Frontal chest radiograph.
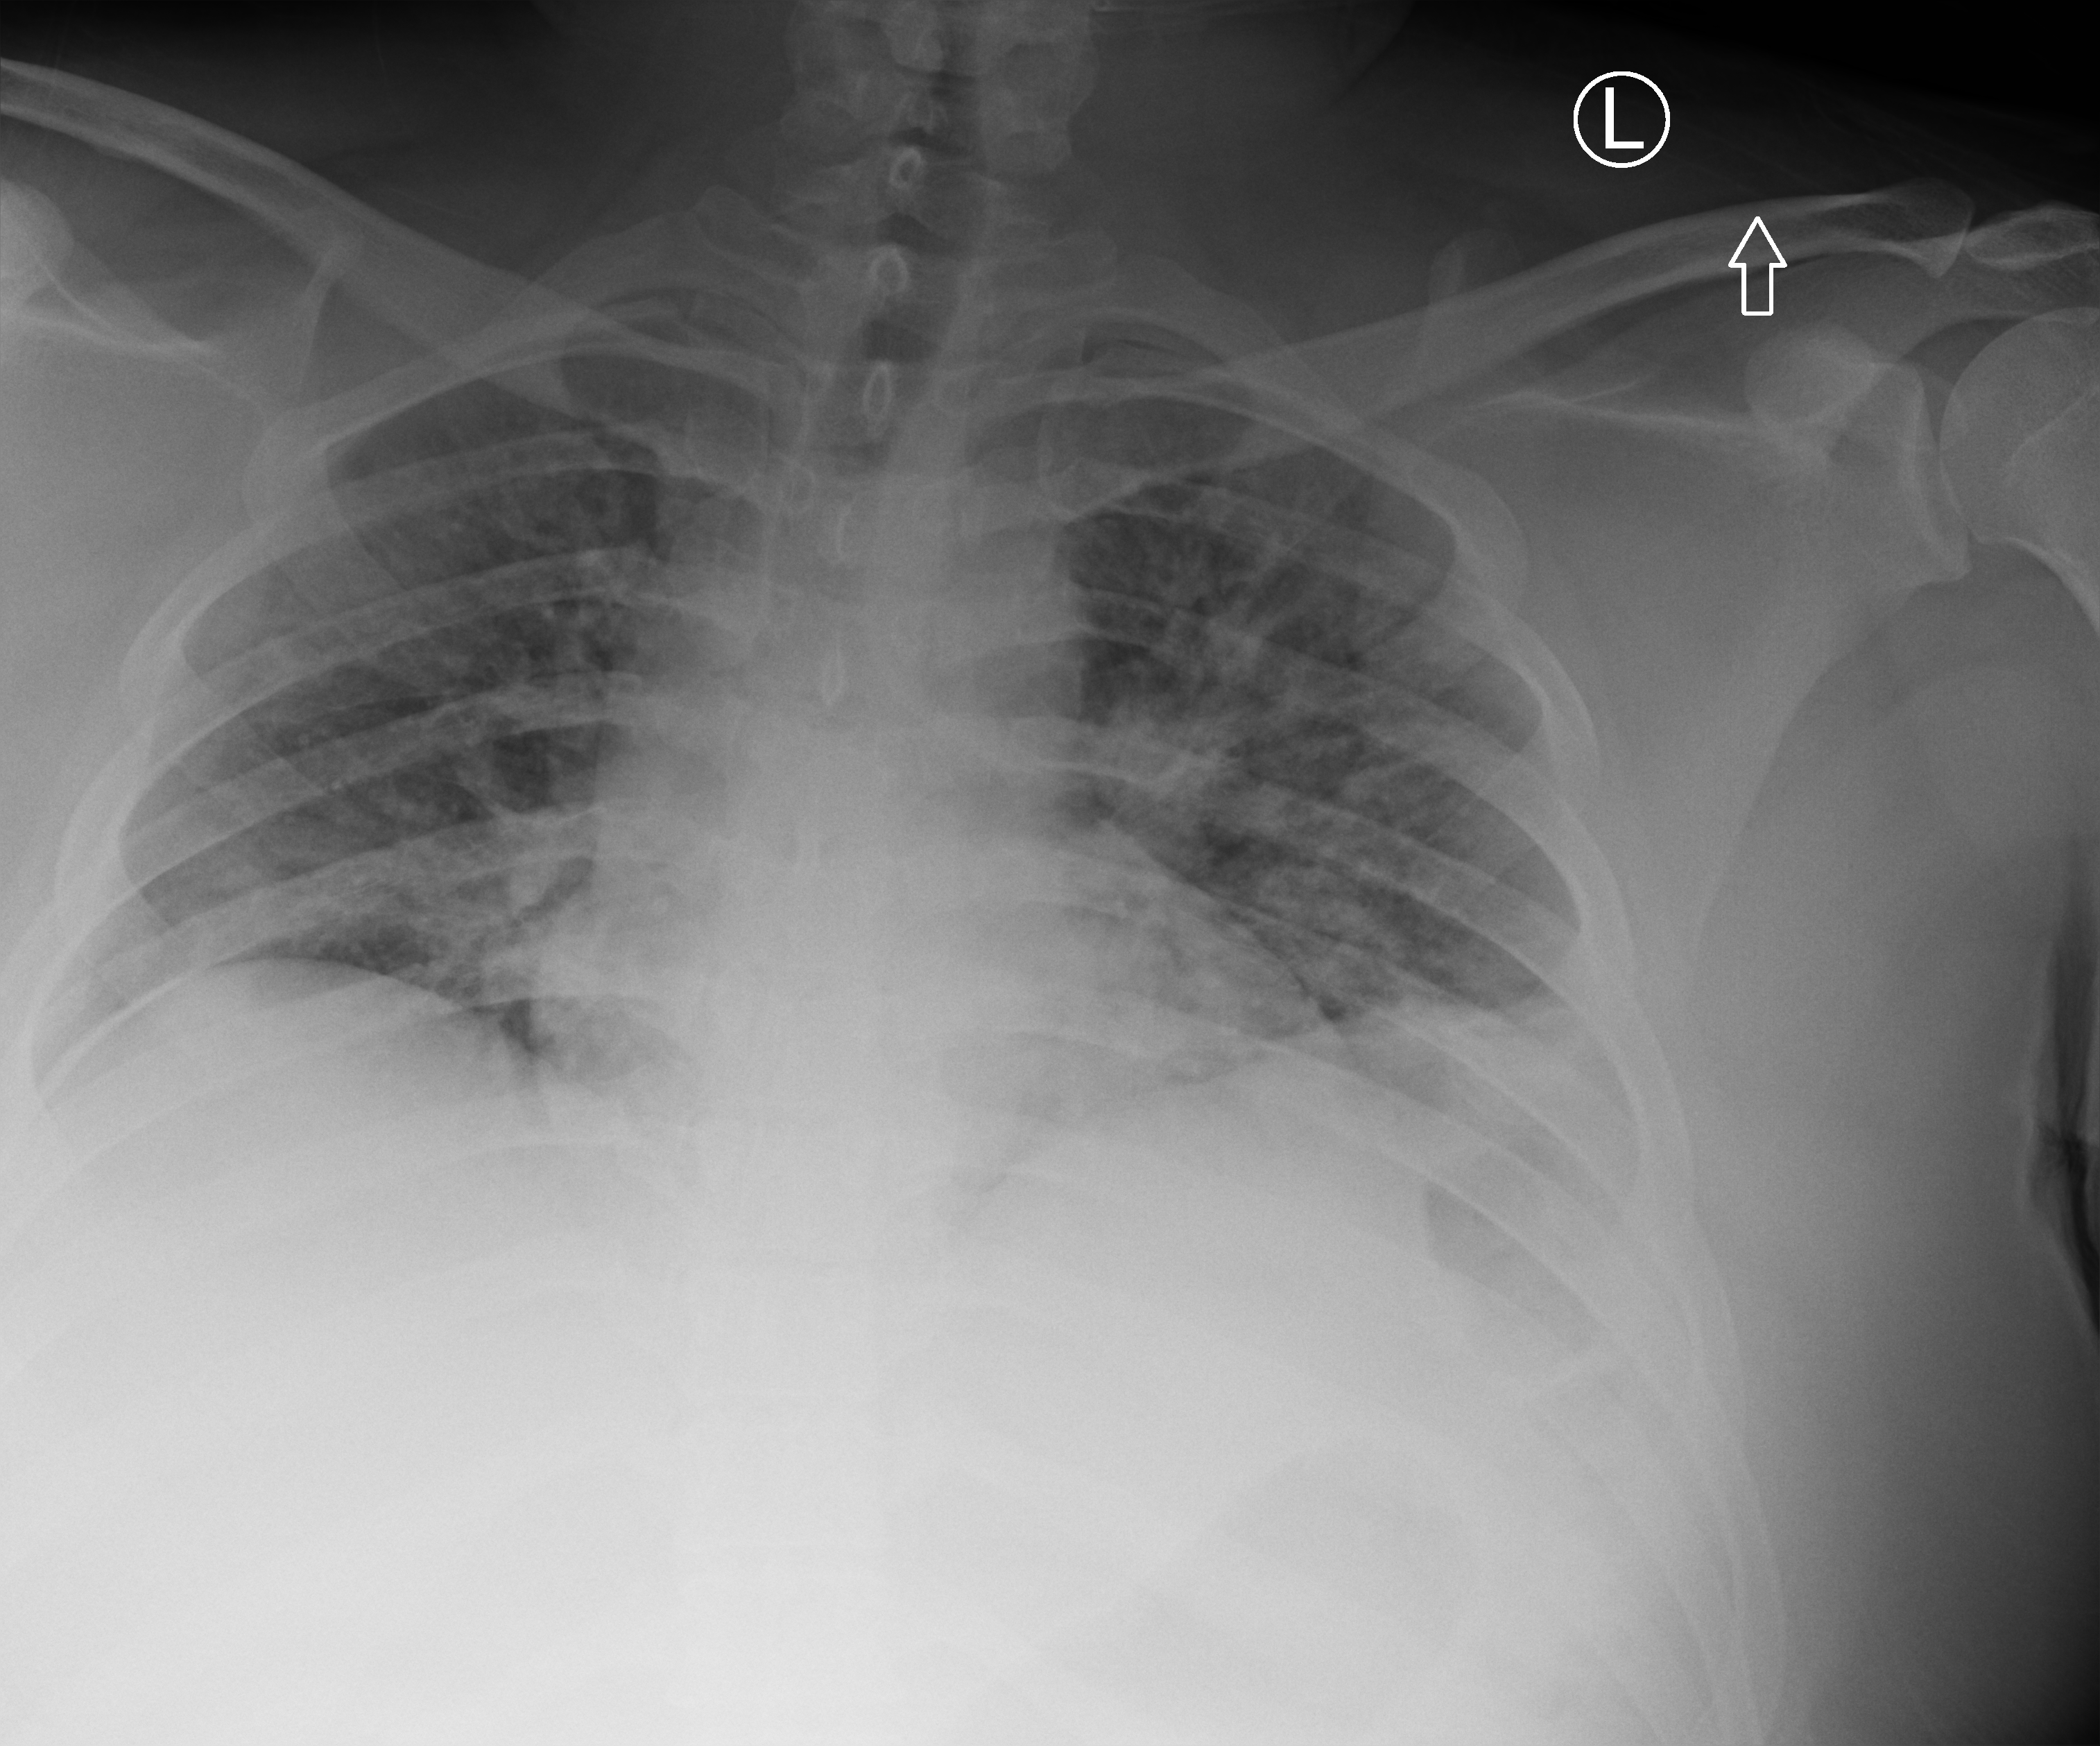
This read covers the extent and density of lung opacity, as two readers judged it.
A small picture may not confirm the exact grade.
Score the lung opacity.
Right lung: mixed opacity, mostly ground-glass, involving up to 50% (readers differ). Left lung: mixed opacity, mostly ground-glass, involving 51–100% (readers differ).